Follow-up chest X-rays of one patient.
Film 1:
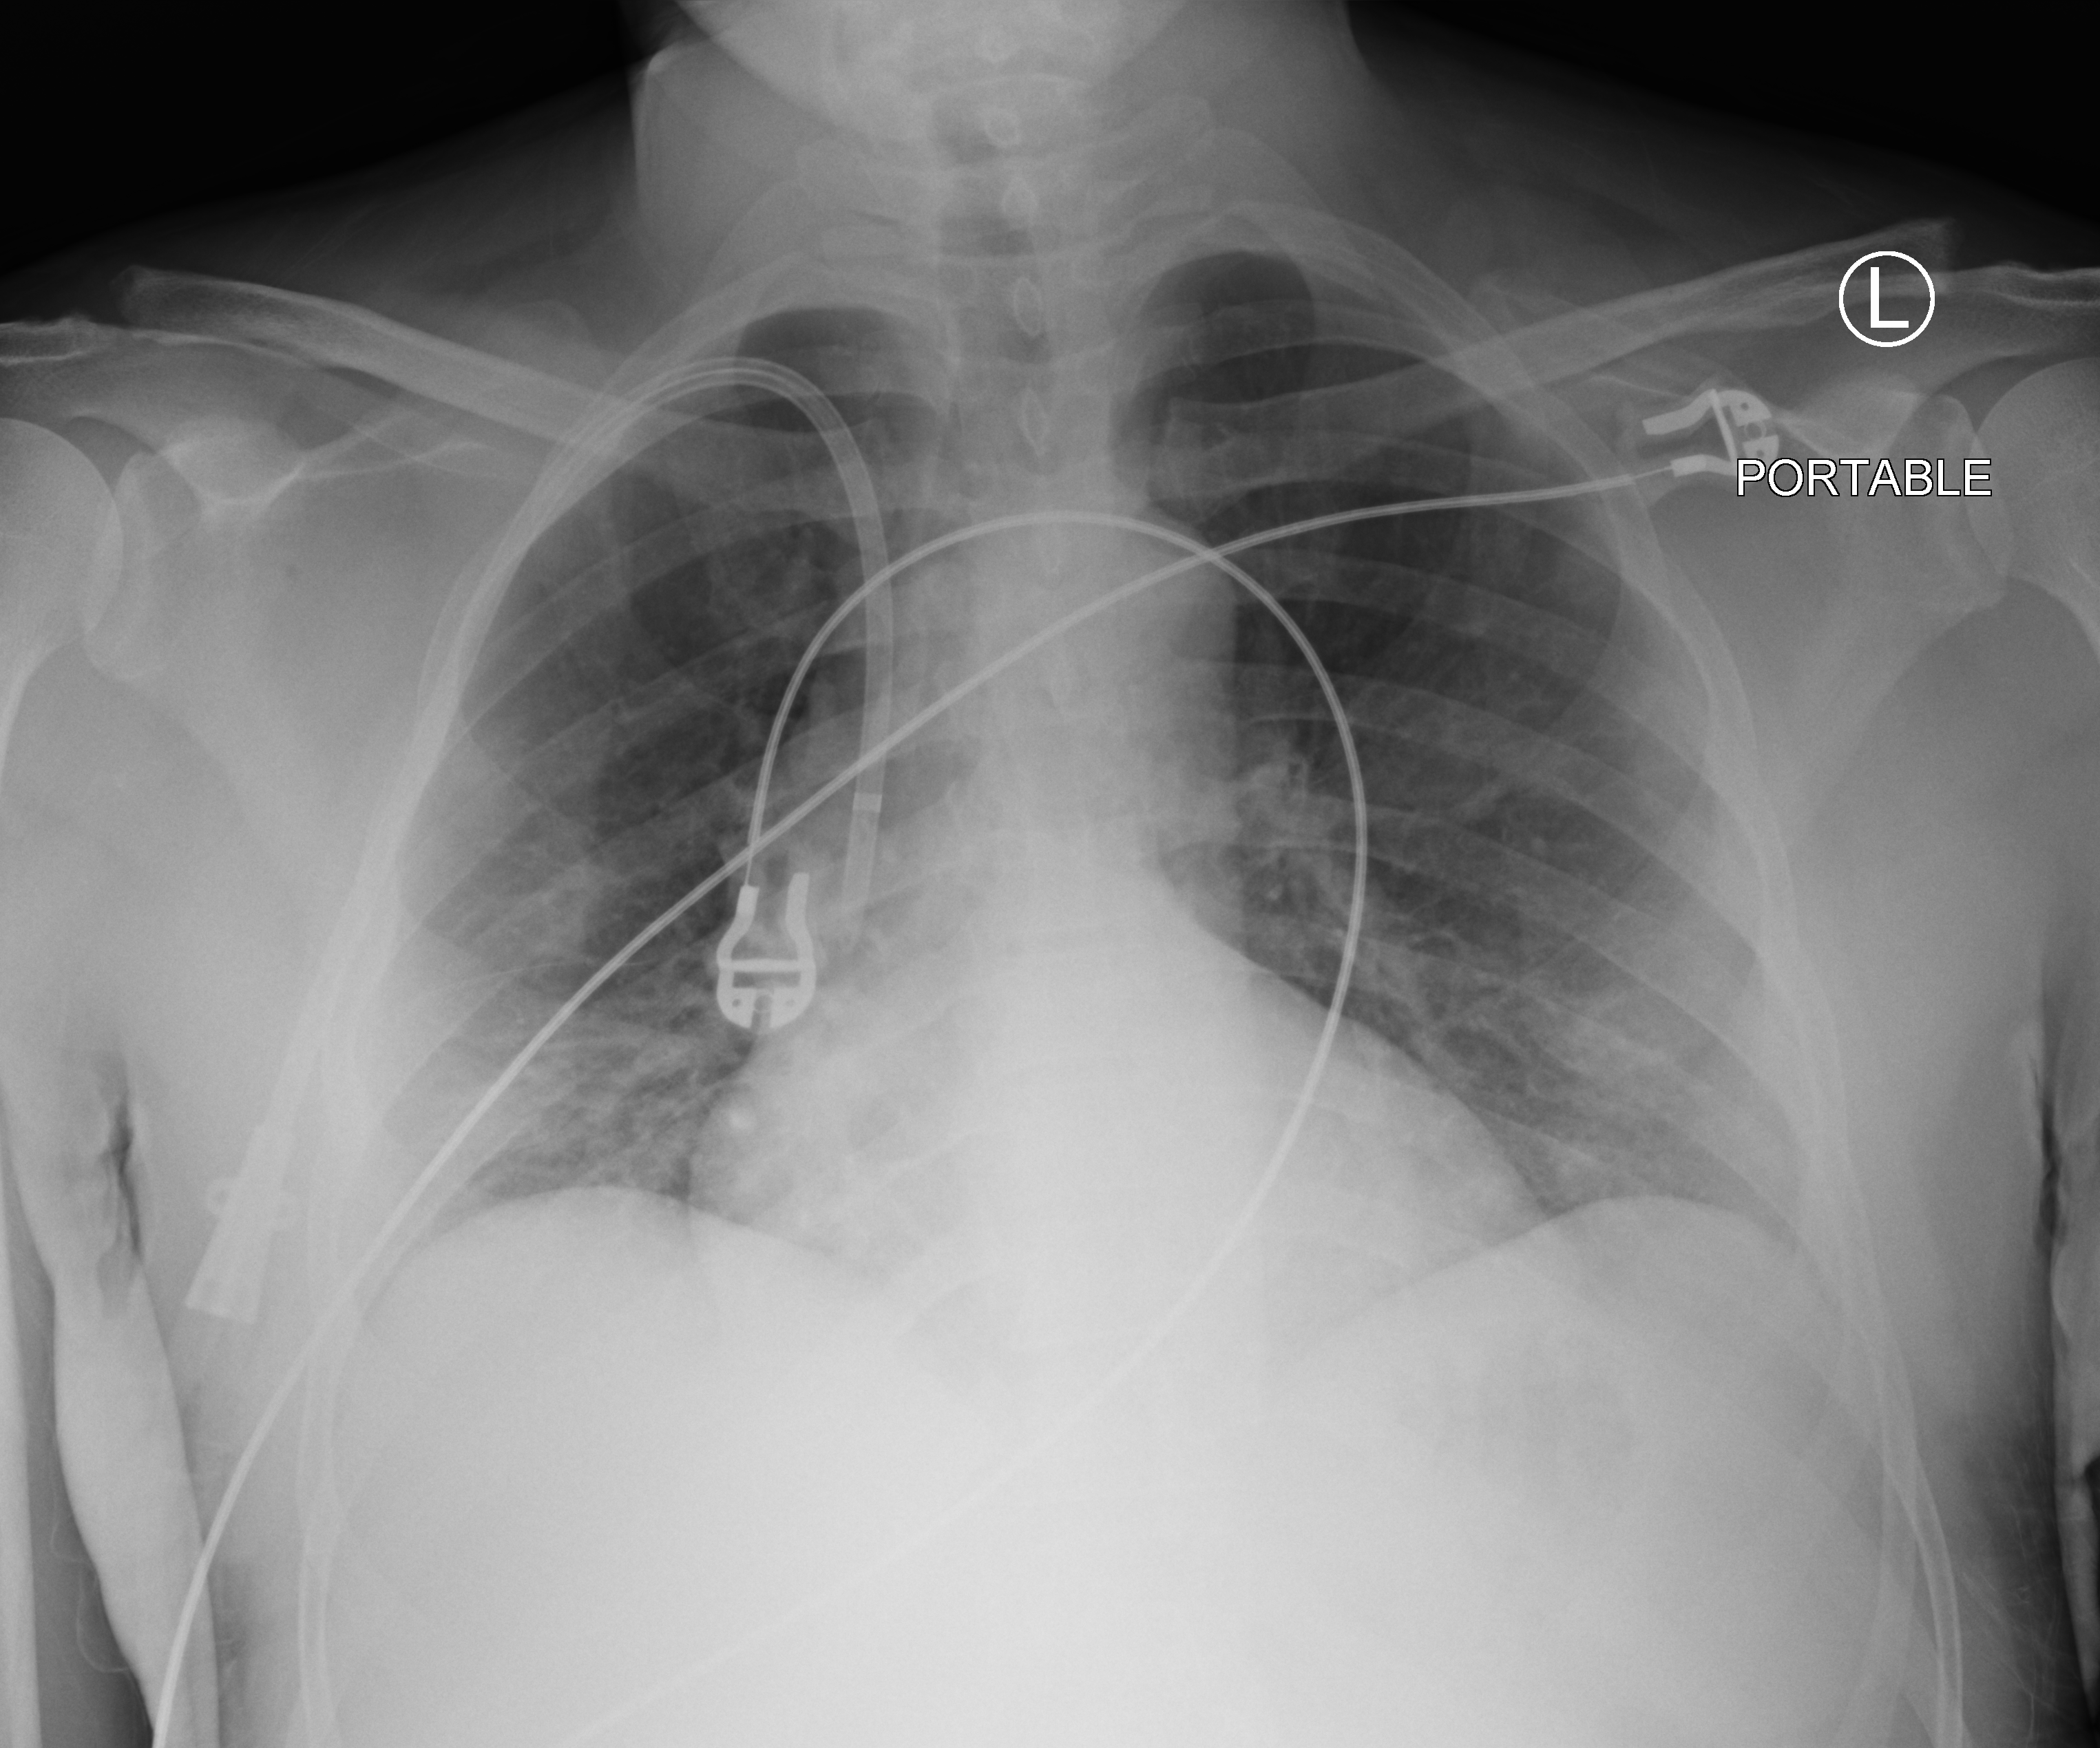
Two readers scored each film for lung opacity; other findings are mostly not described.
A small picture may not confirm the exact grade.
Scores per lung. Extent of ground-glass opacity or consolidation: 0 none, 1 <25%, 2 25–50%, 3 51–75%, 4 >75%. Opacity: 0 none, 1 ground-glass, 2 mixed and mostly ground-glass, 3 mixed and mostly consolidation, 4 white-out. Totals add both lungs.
{"reads": [{"right_extent": 2, "right_opacity": 1, "left_extent": 2, "left_opacity": 1}, {"right_extent": 1, "right_opacity": 1, "left_extent": 1, "left_opacity": 1}]}
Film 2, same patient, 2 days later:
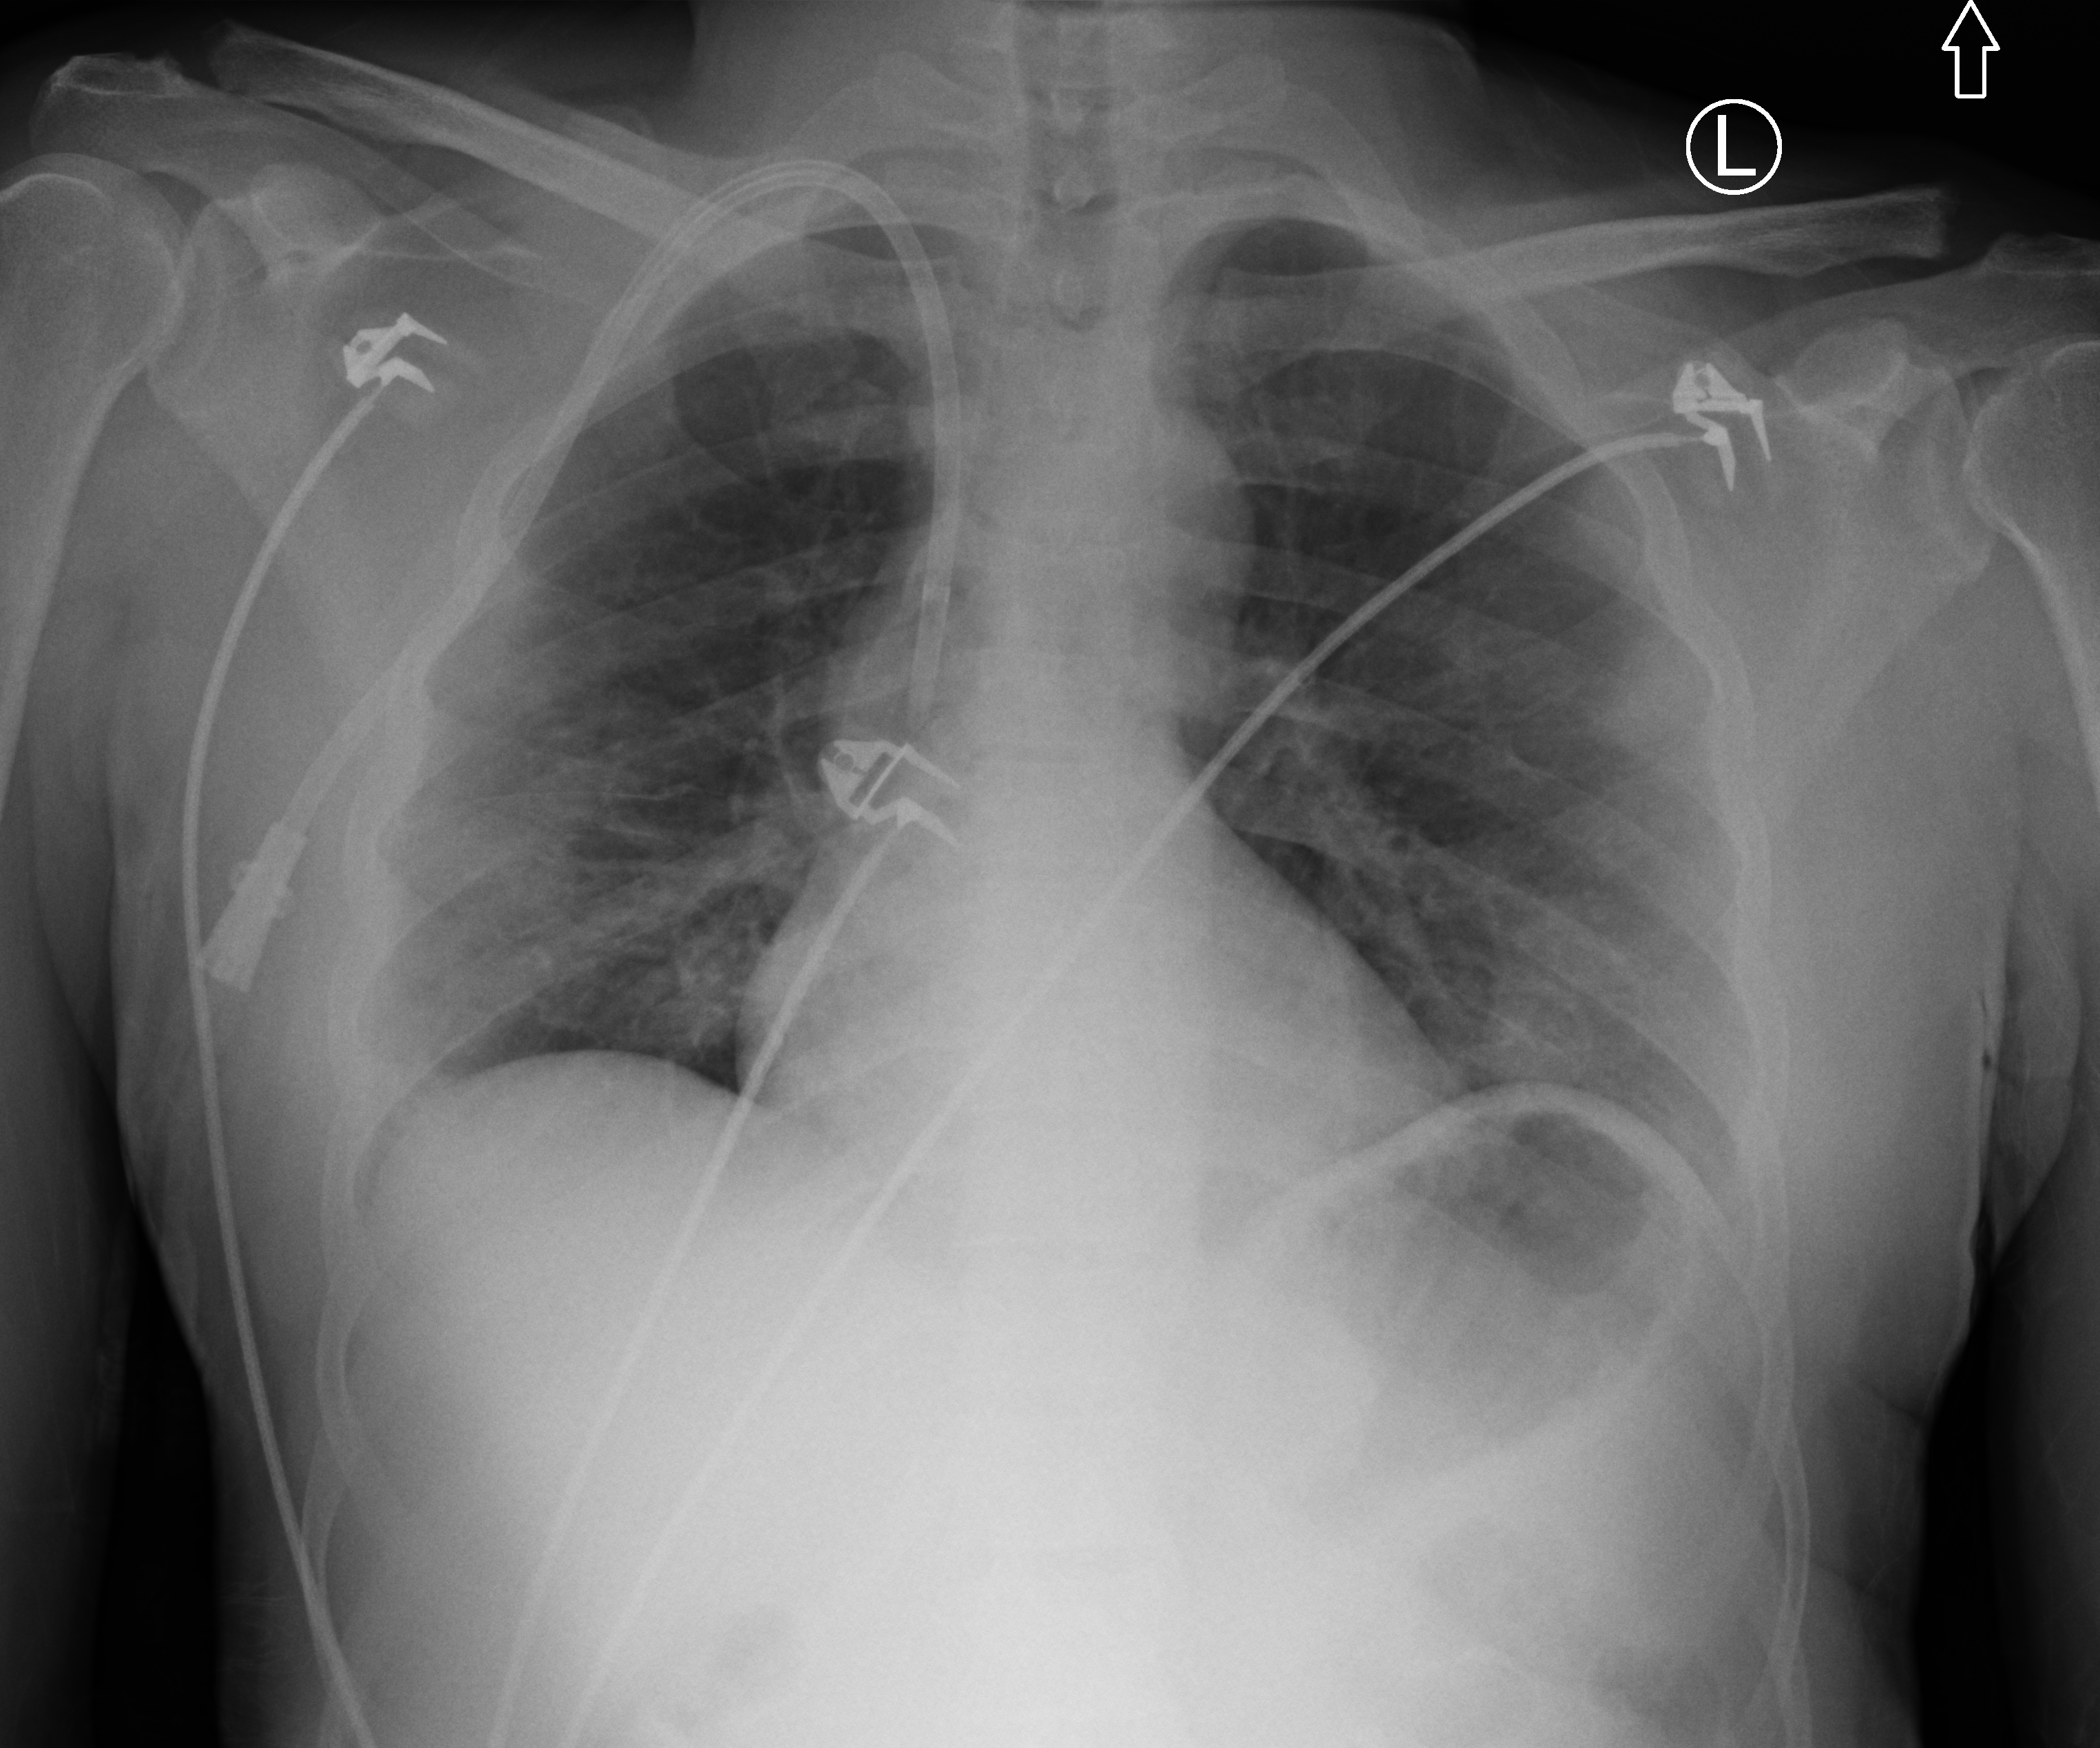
{"reads": [{"right_extent": 2, "right_opacity": 2, "left_extent": 2, "left_opacity": 2}, {"right_extent": 1, "right_opacity": 1, "left_extent": 1, "left_opacity": 1}]}
The first and last films have the same mean total extent, 3 of 8.